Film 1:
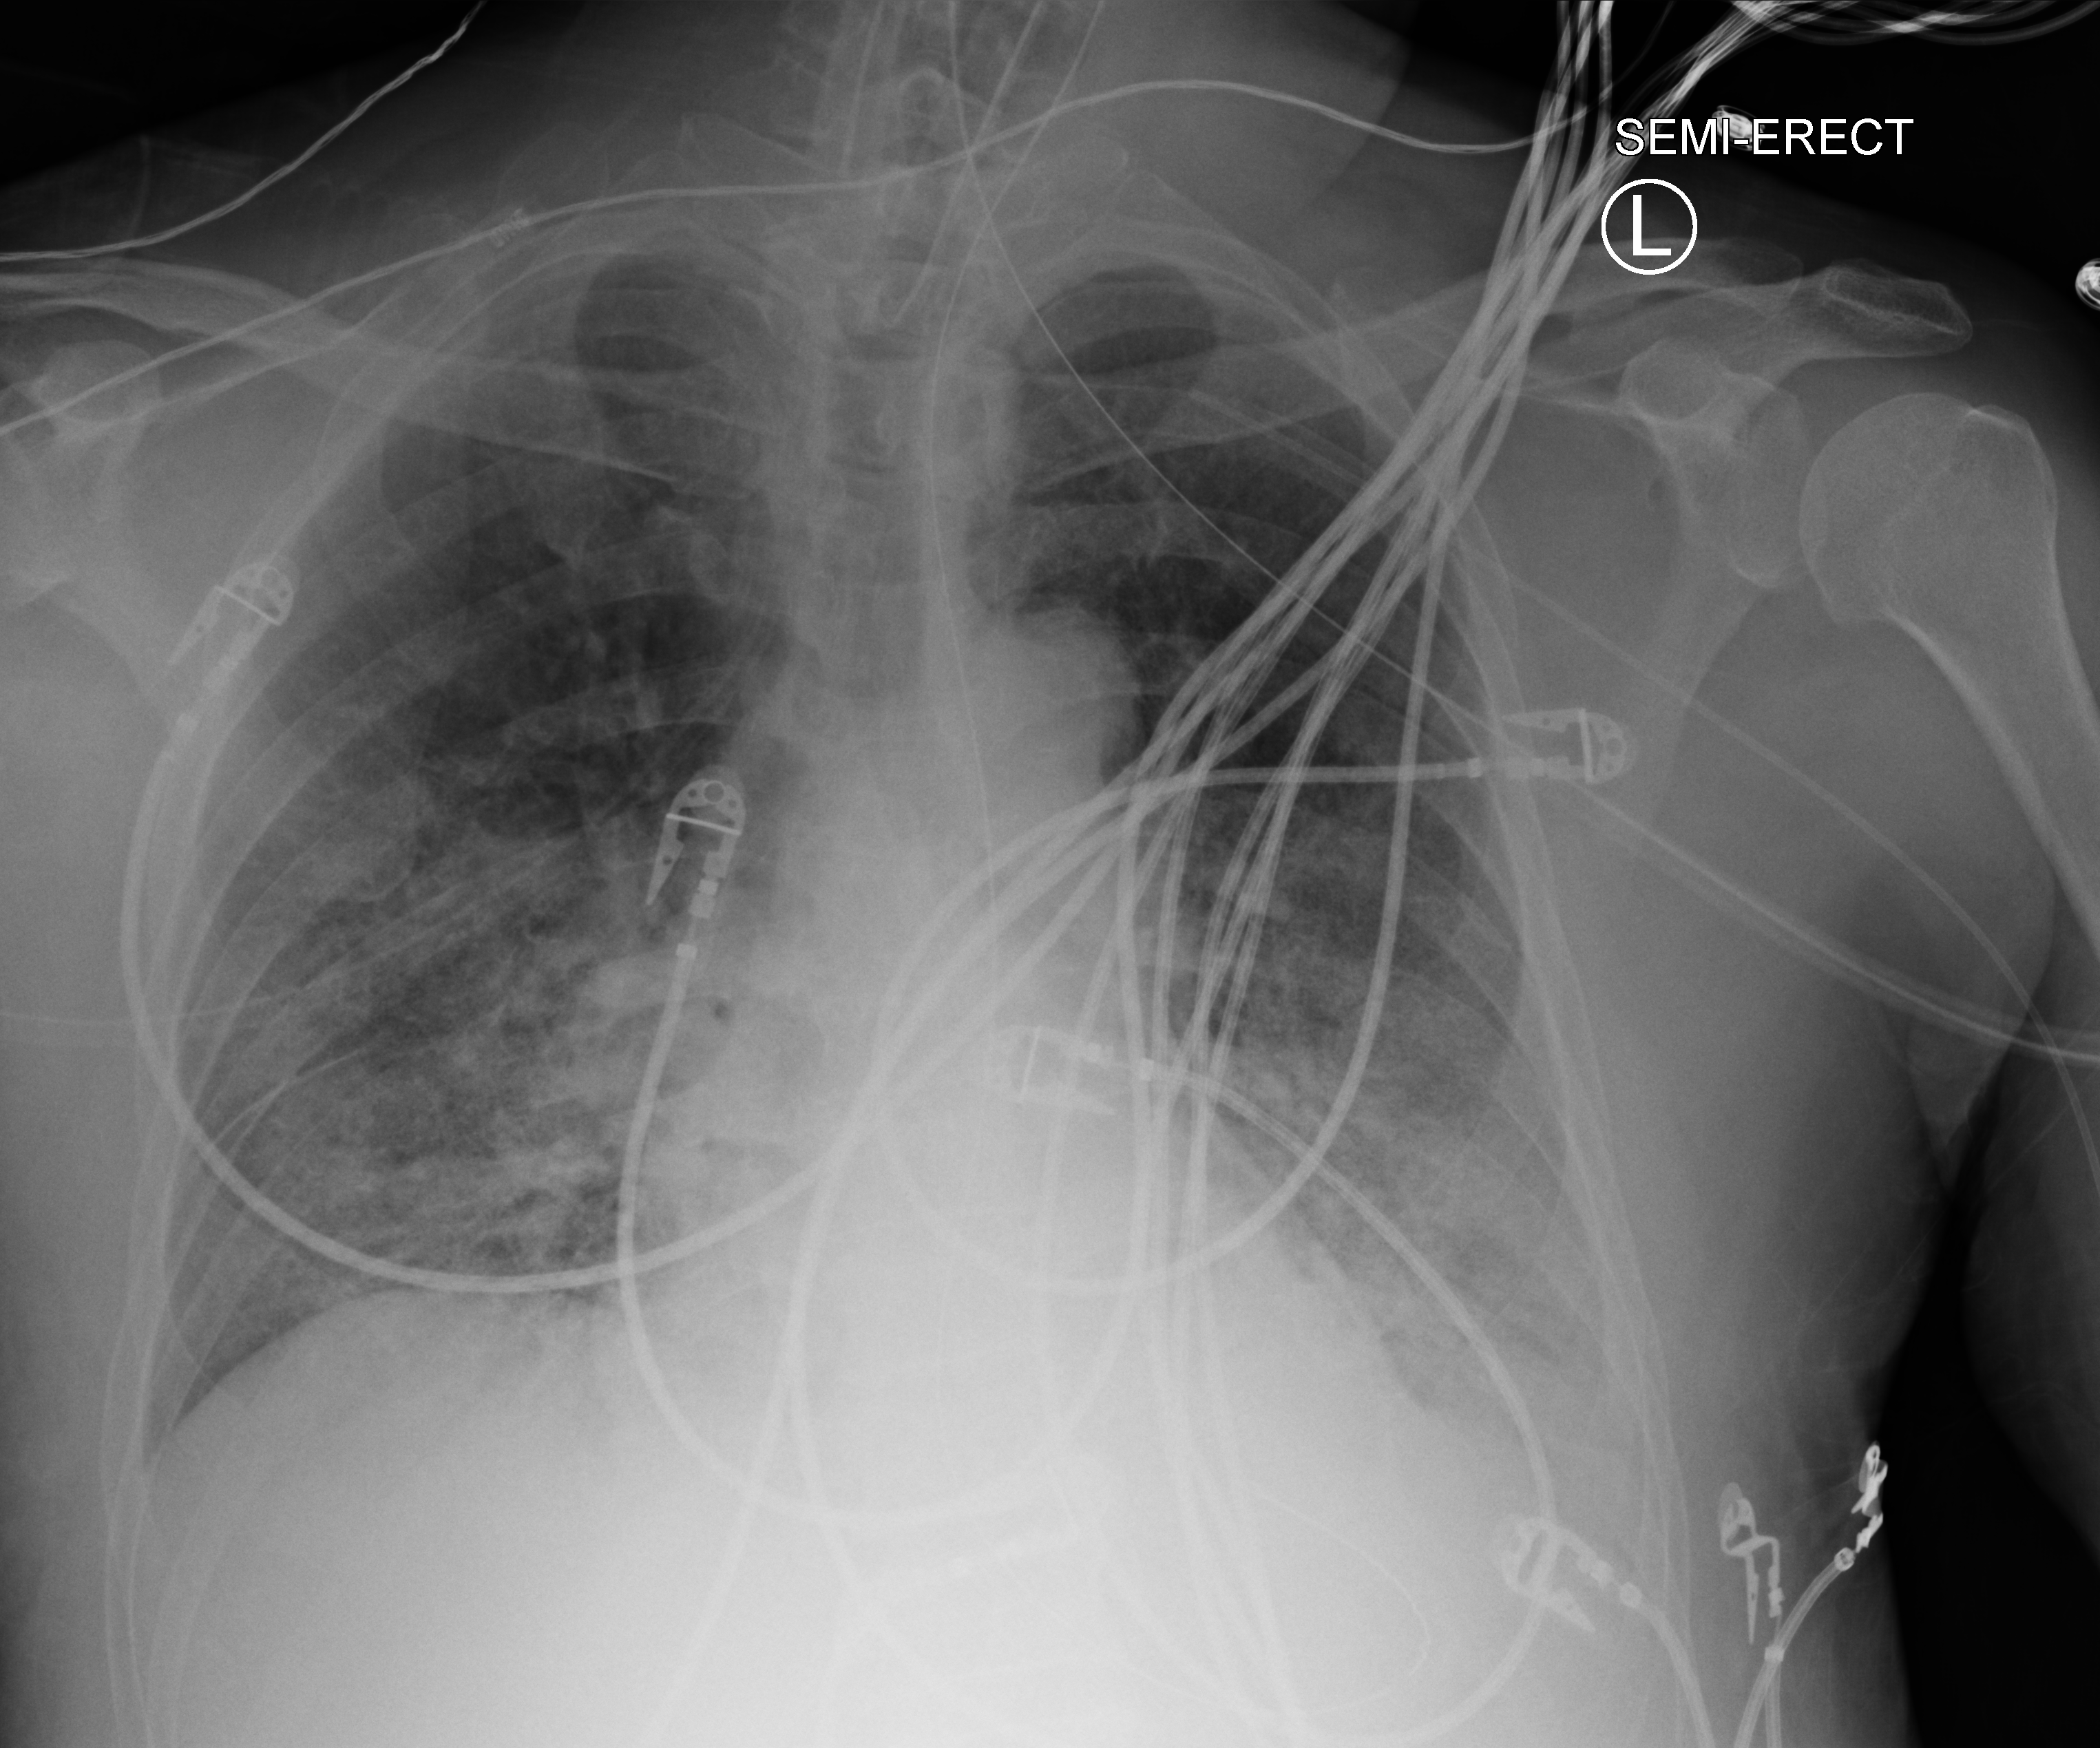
Frontal chest radiograph.
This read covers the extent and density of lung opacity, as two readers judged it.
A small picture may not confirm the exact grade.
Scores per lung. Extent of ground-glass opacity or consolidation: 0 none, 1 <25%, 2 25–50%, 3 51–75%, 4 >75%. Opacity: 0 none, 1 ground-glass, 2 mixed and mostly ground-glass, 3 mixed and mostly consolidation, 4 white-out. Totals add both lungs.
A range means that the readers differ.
Right lung extent 2–3, opacity 1–2; left lung extent 2–3, opacity 1–2. Mean totals: extent 5 of 8, opacity 3 of 8.
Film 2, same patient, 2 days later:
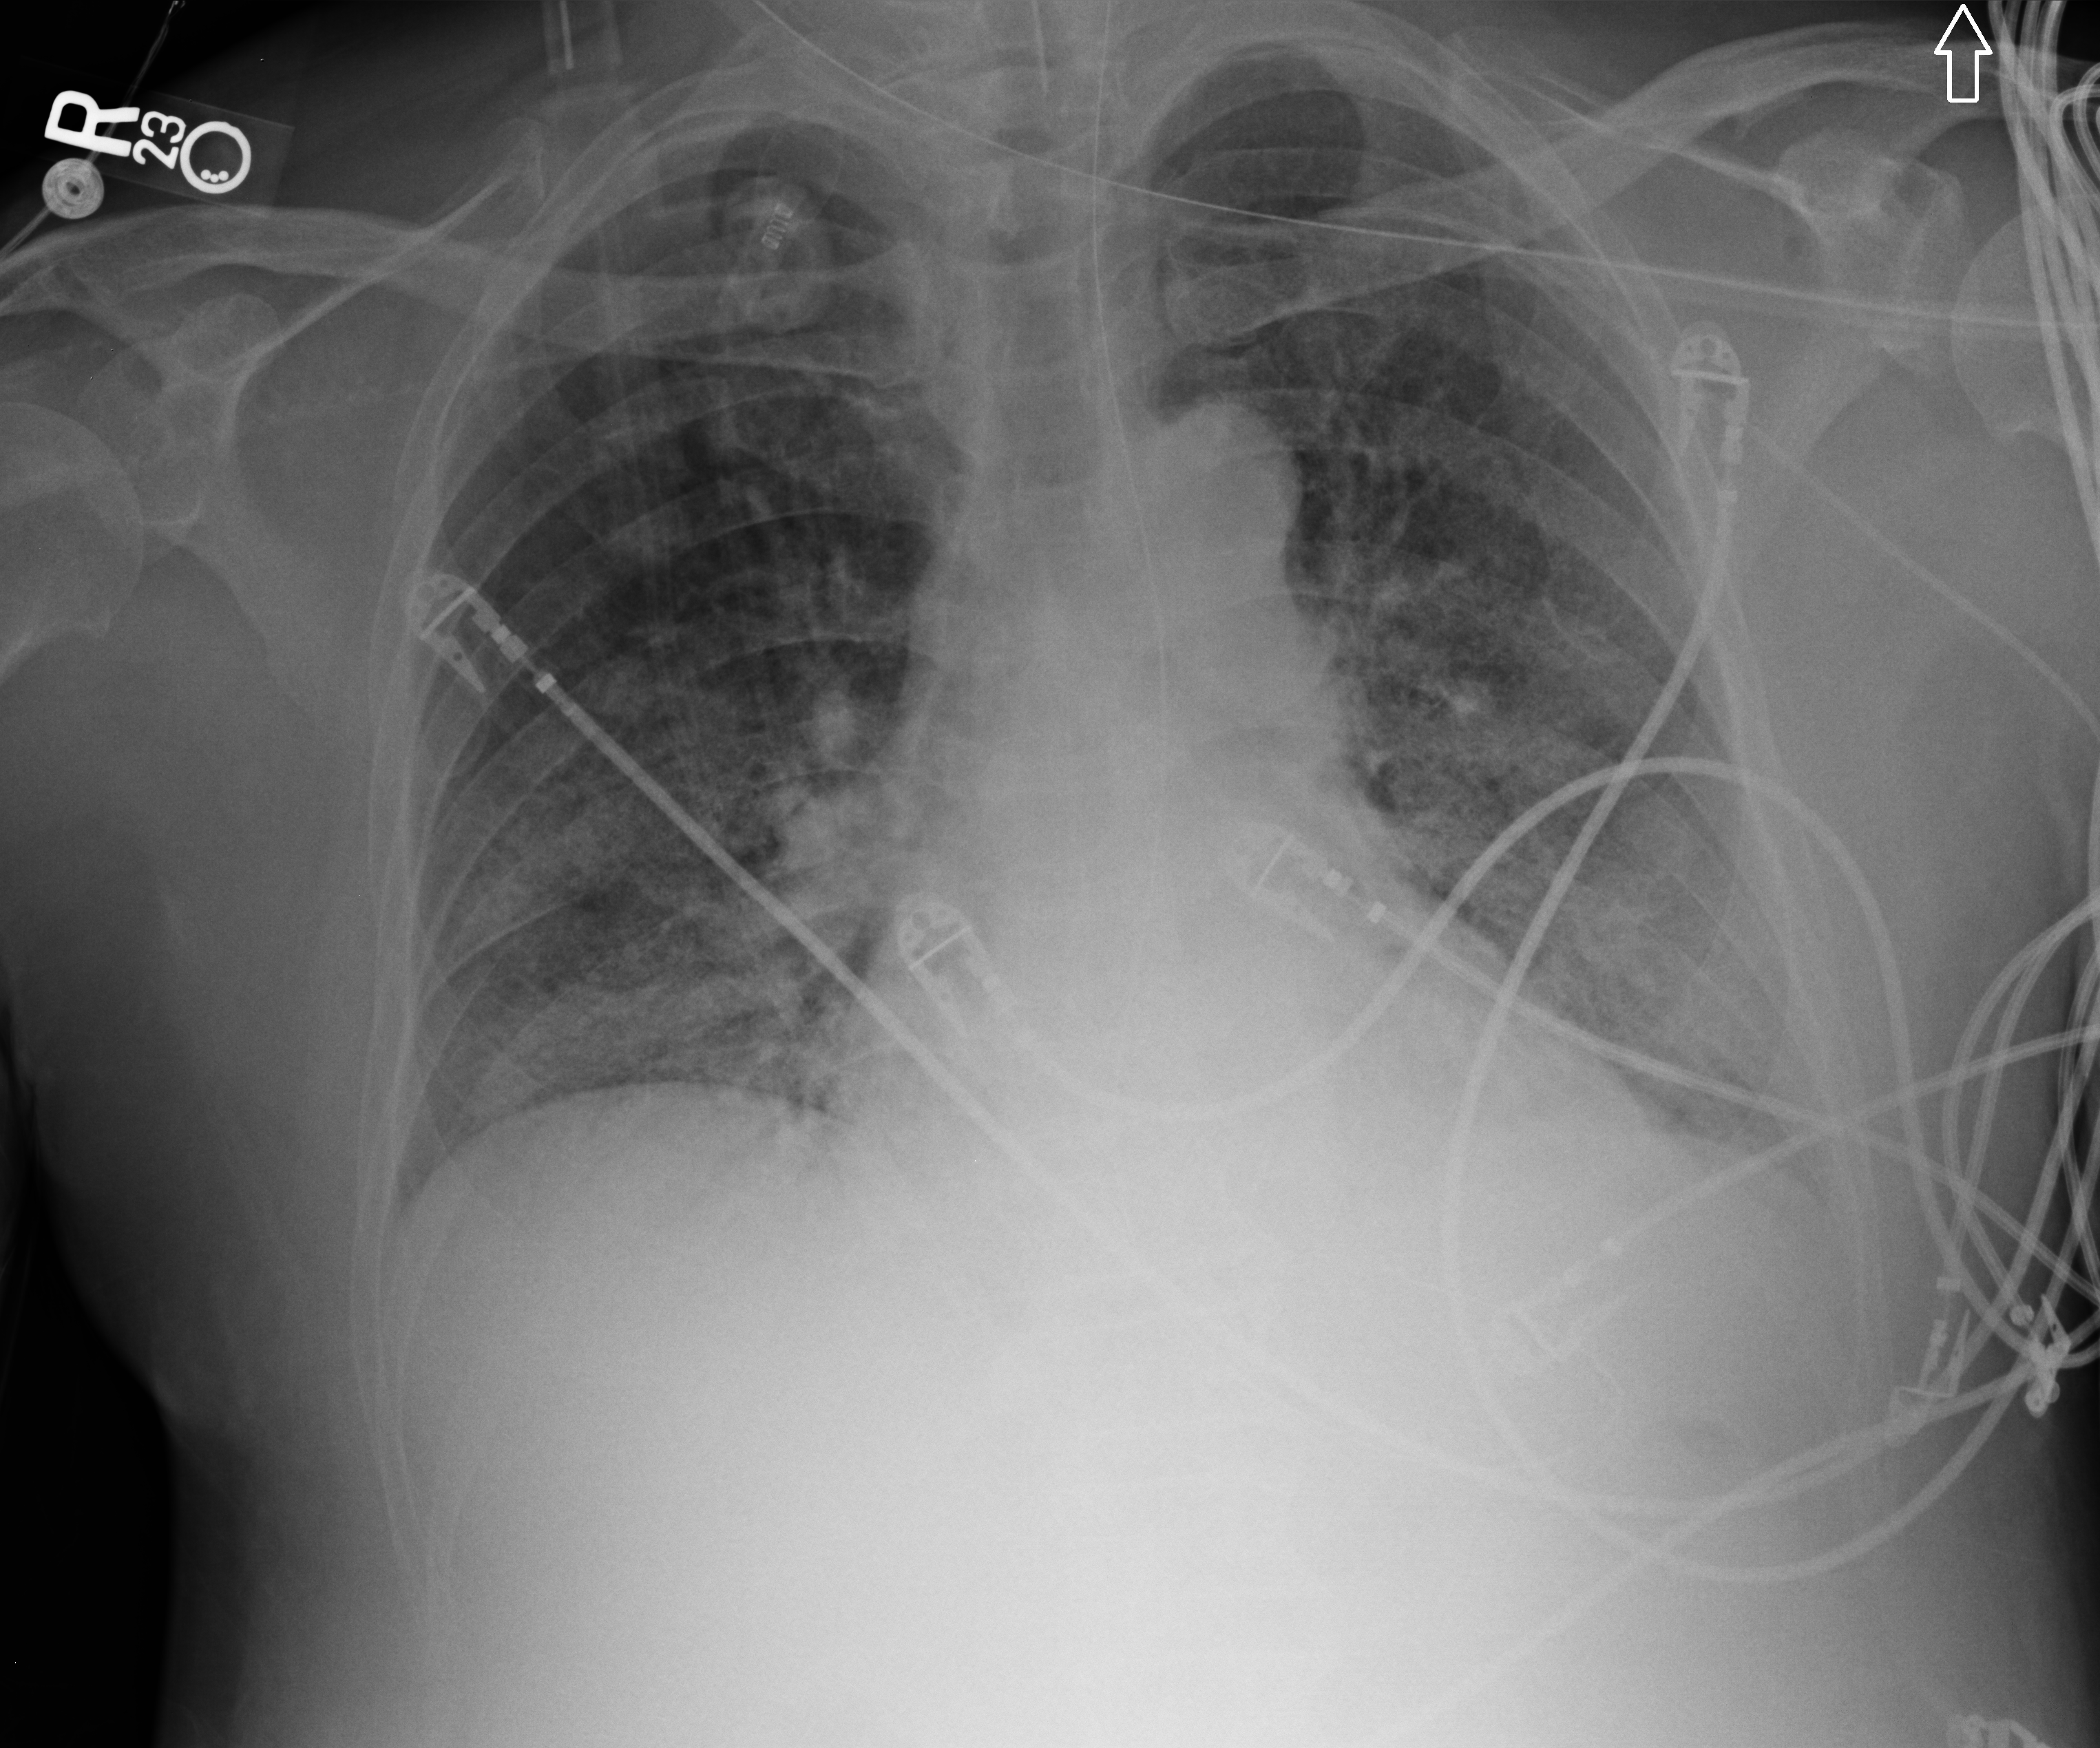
Right lung extent 2, opacity 1; left lung extent 2–3, opacity 1–2. Mean totals: extent 4.5 of 8, opacity 2.5 of 8.
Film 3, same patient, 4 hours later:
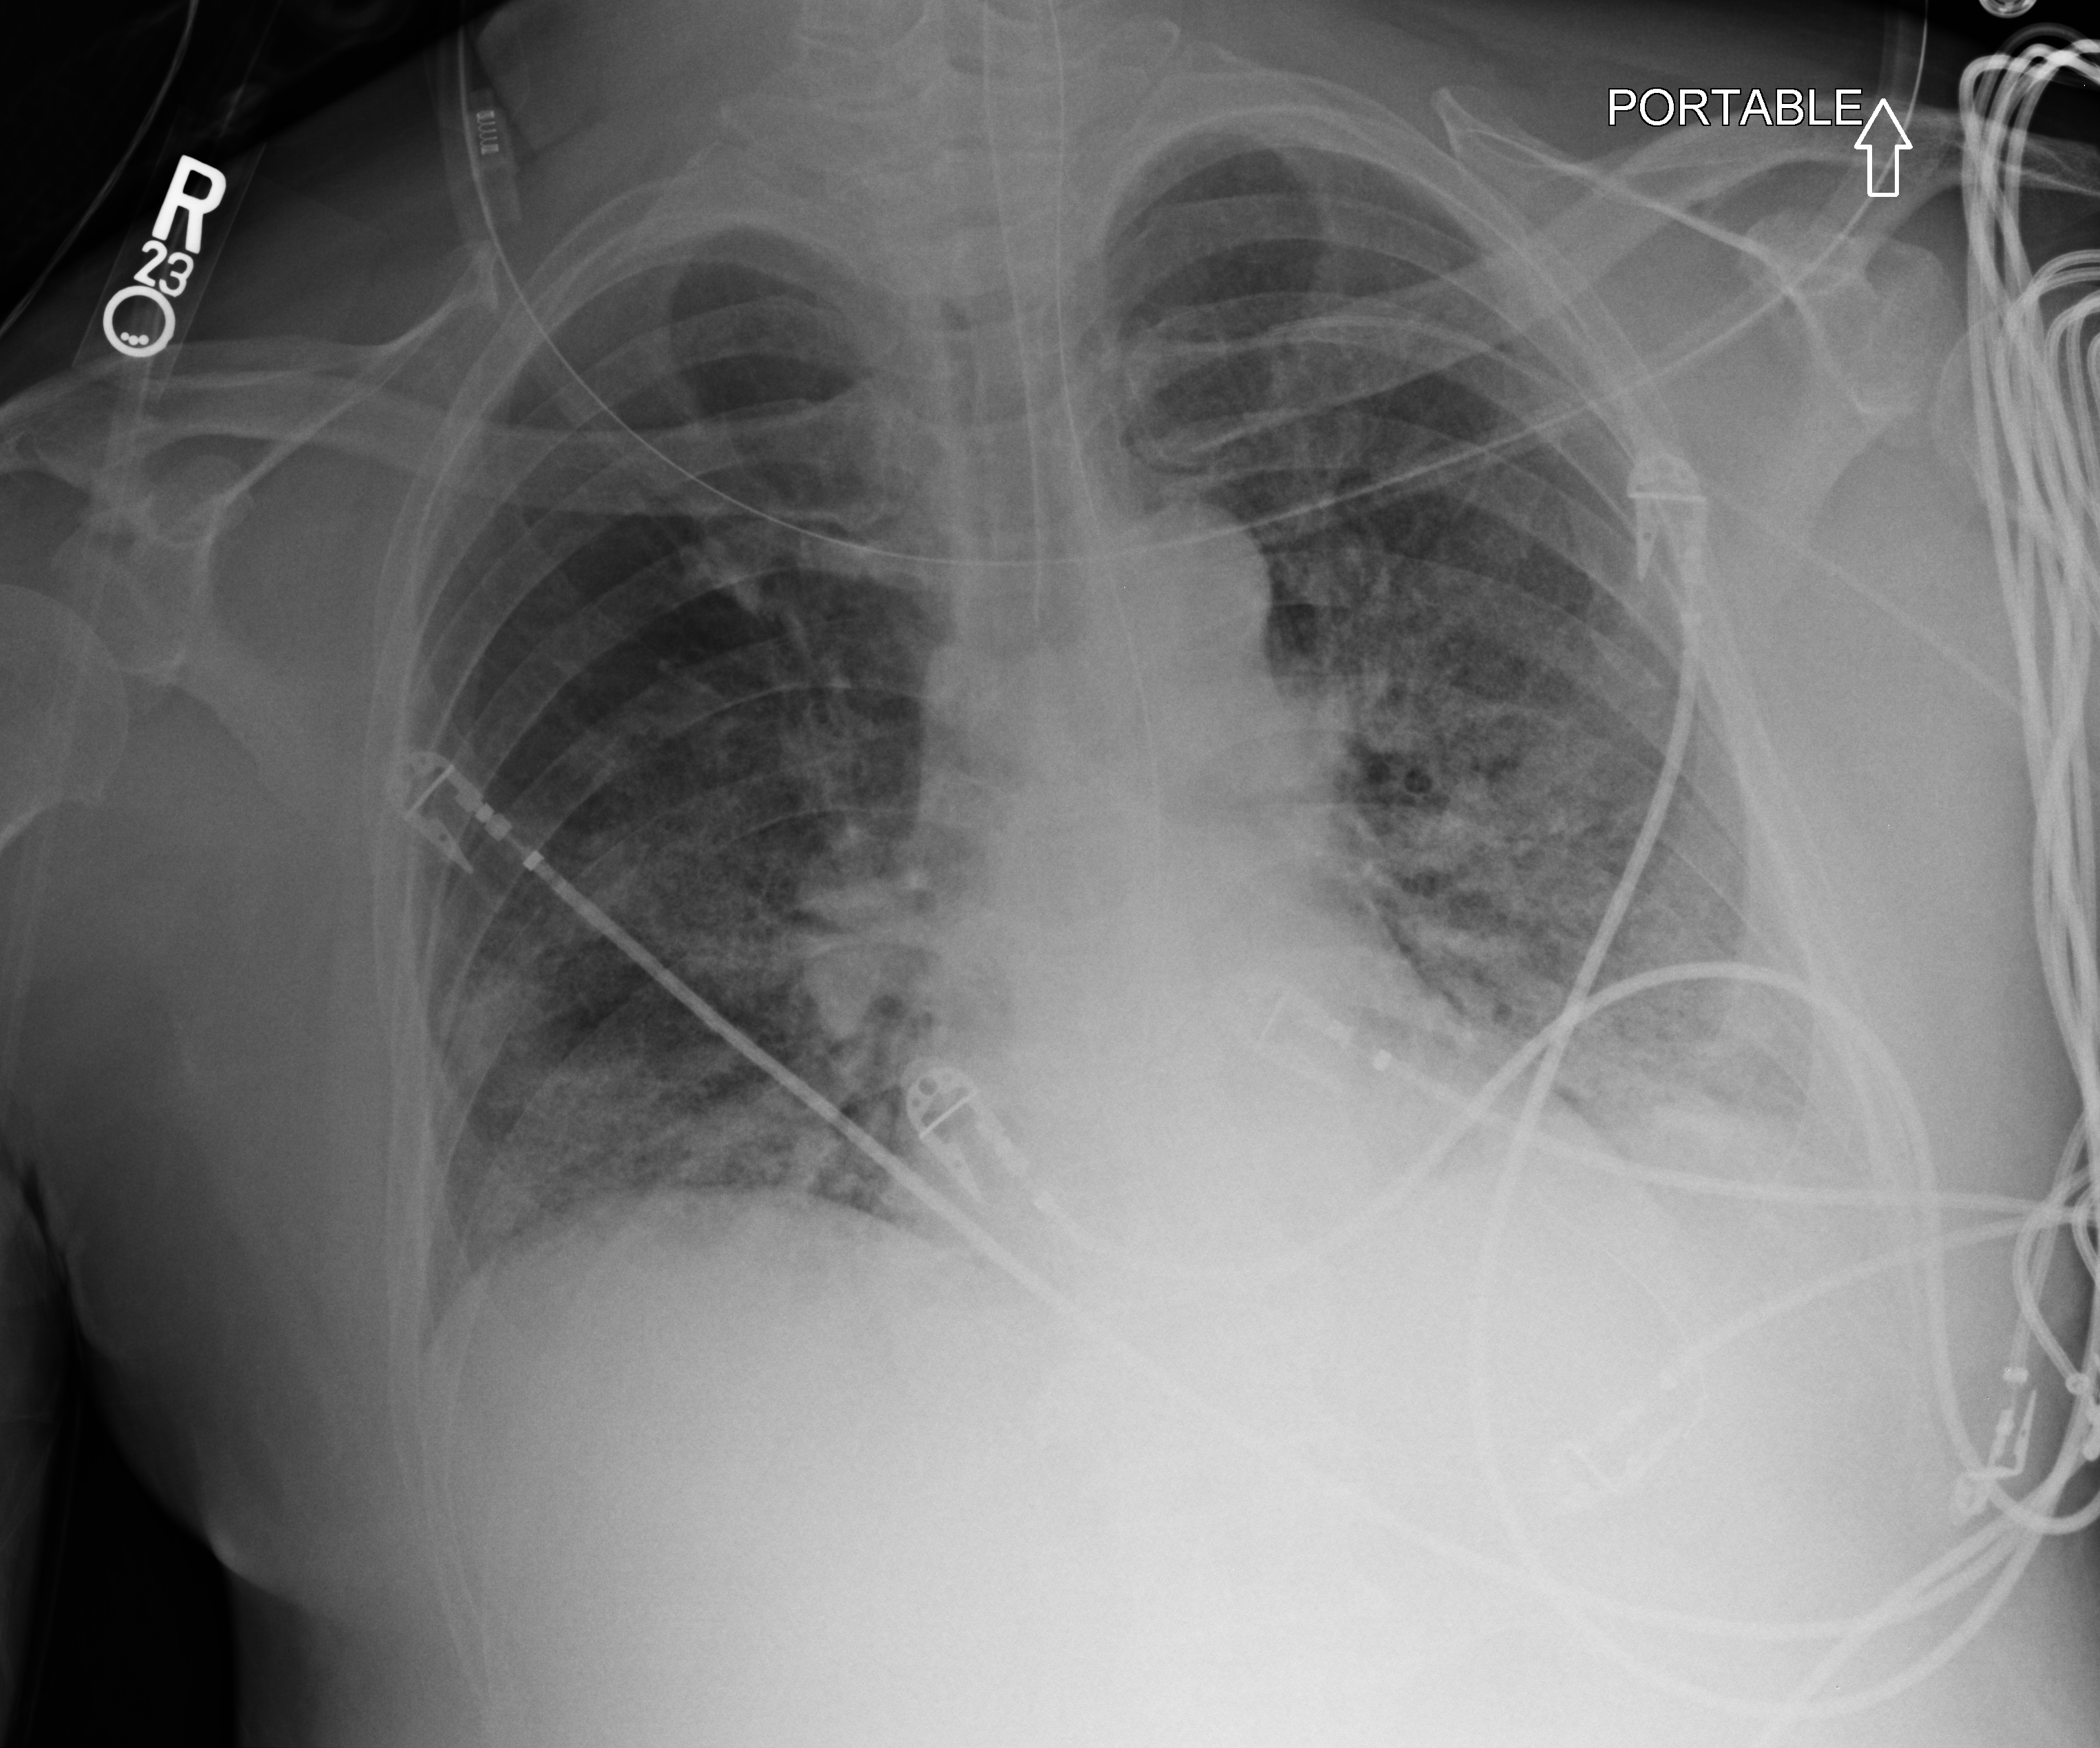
Right lung extent 2, opacity 1–2; left lung extent 2–3, opacity 1–2. Mean totals: extent 4.5 of 8, opacity 3 of 8.
Mean total extent fell from 5 of 8 on the first film to 4.5 on the last.